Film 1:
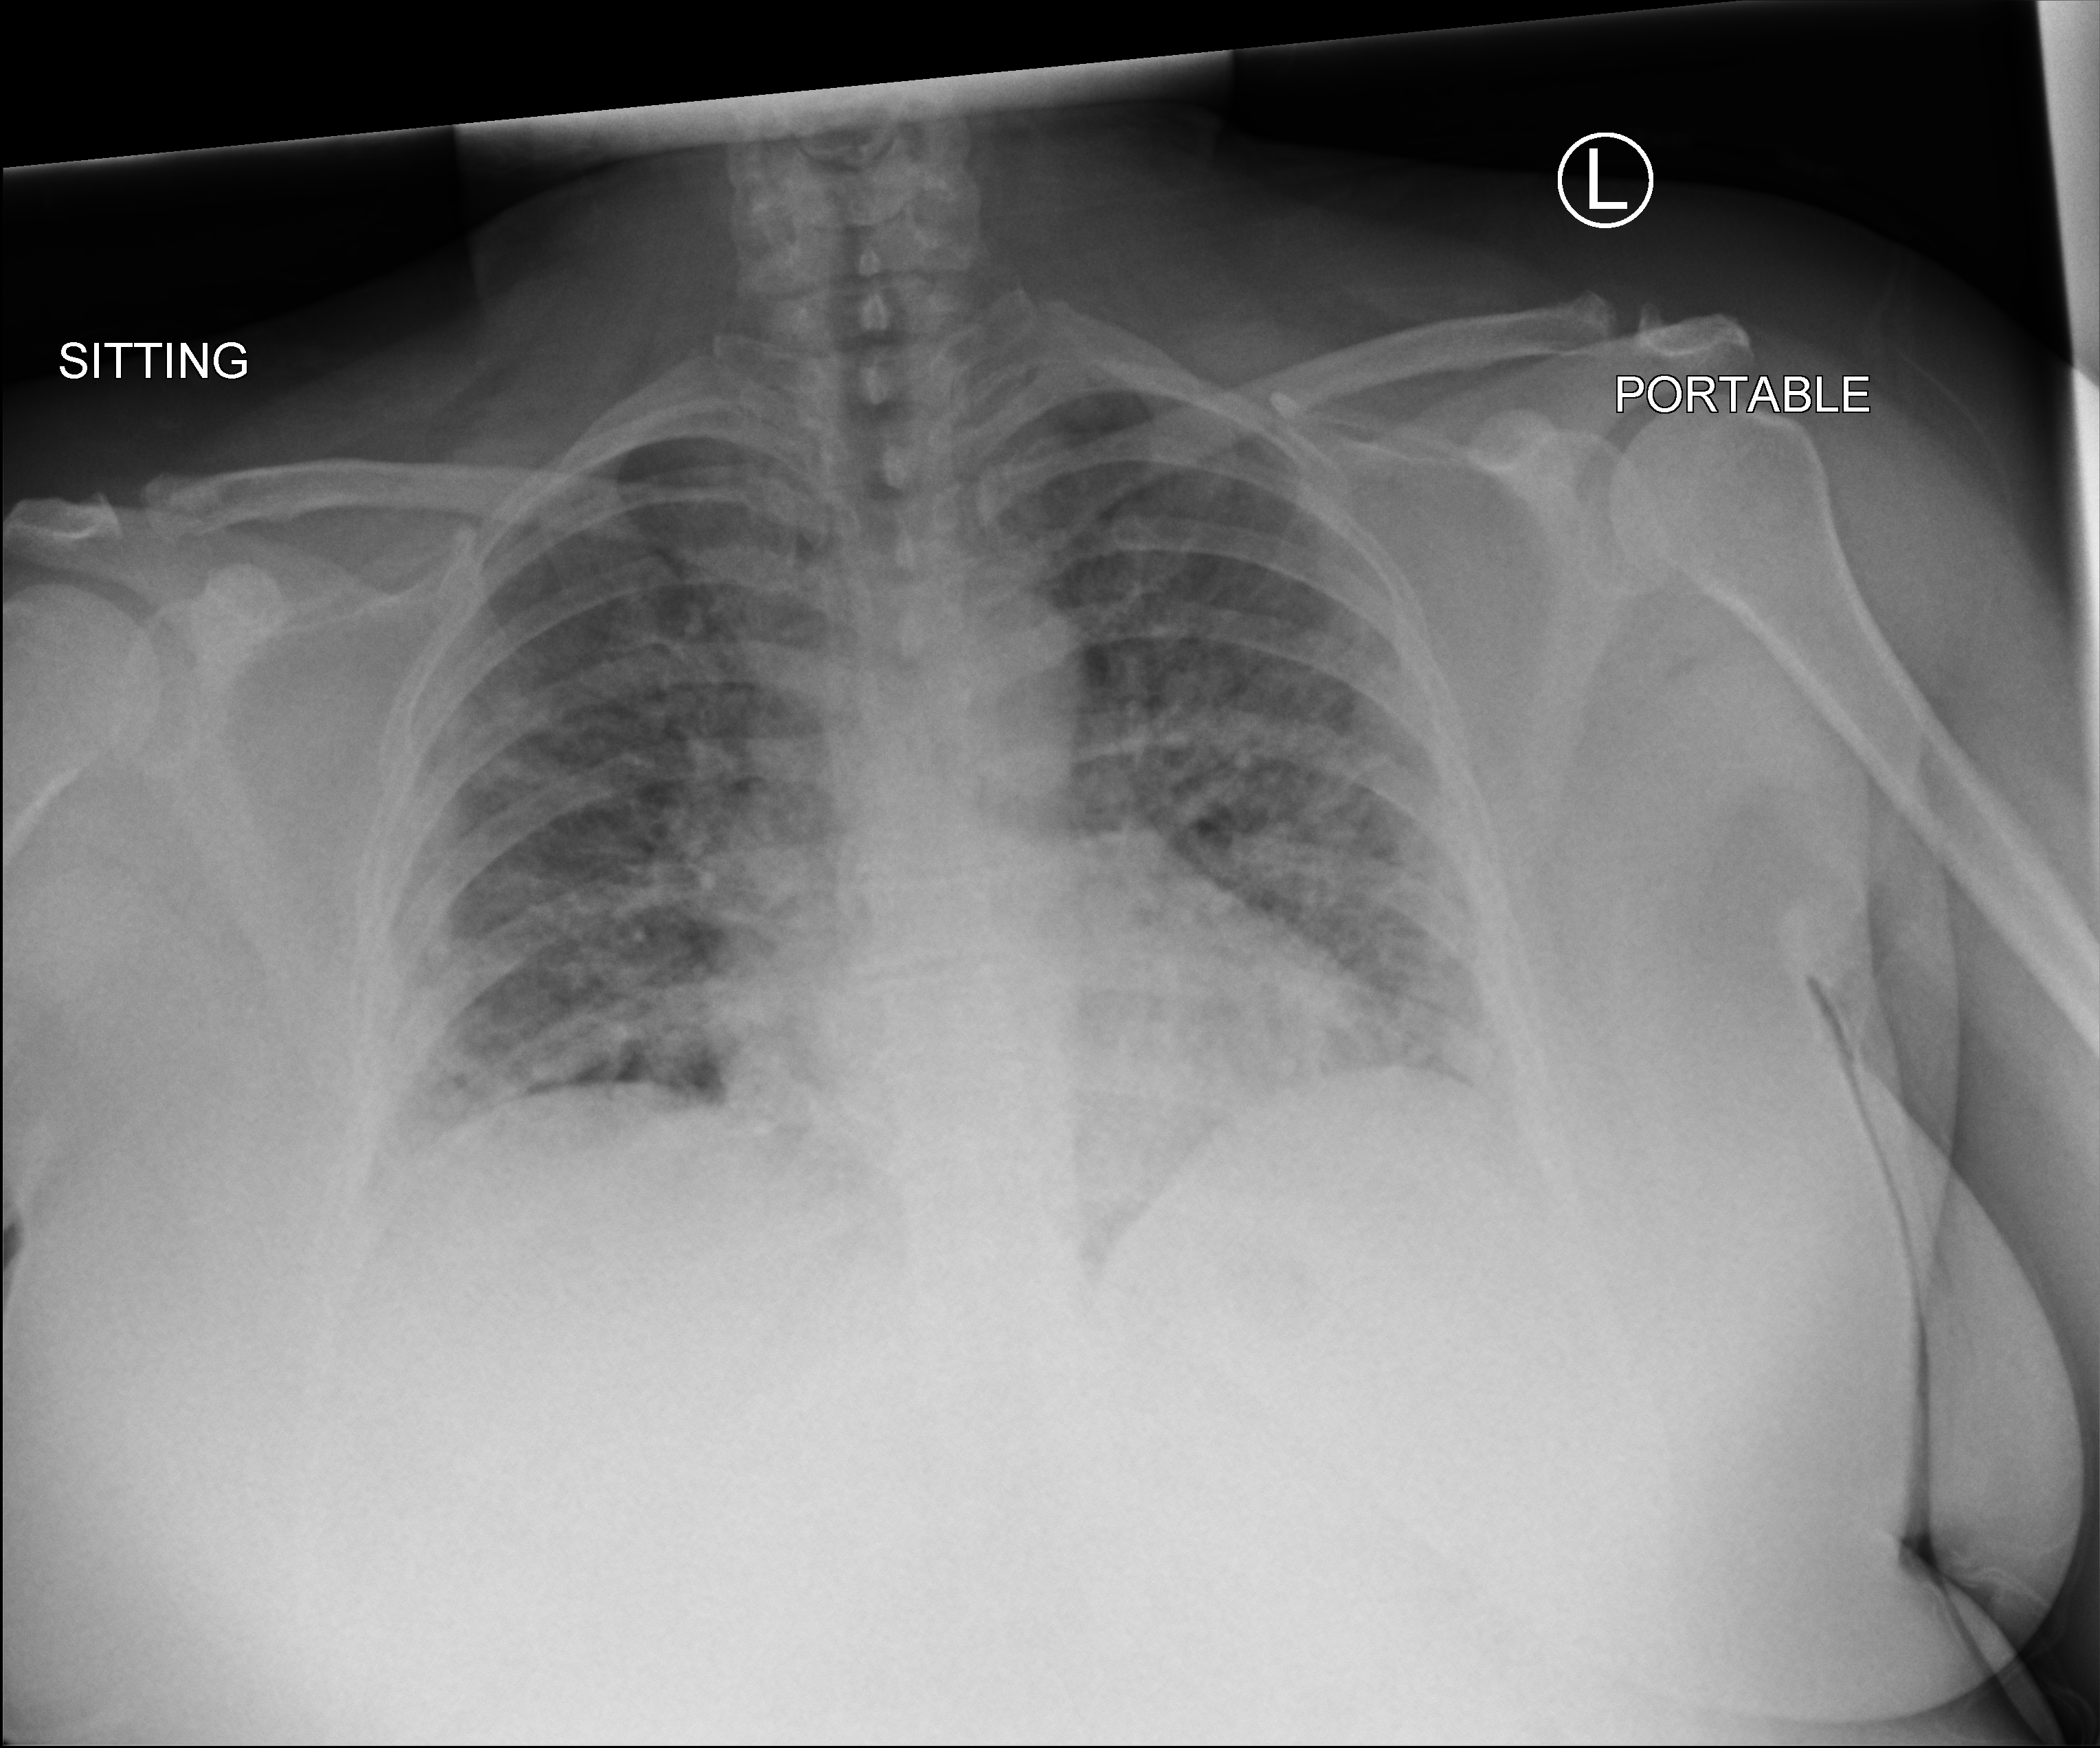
Frontal chest radiograph.
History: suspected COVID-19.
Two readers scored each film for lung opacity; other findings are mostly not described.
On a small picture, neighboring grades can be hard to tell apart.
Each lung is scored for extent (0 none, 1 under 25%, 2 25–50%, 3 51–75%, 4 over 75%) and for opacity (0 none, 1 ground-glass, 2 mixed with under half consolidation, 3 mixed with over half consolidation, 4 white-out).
Reader 1: extent right 3, left 3 (total 6); opacity right 1, left 1 (total 2).
Reader 2: extent right 4, left 4 (total 8); opacity right 1, left 2 (total 3).
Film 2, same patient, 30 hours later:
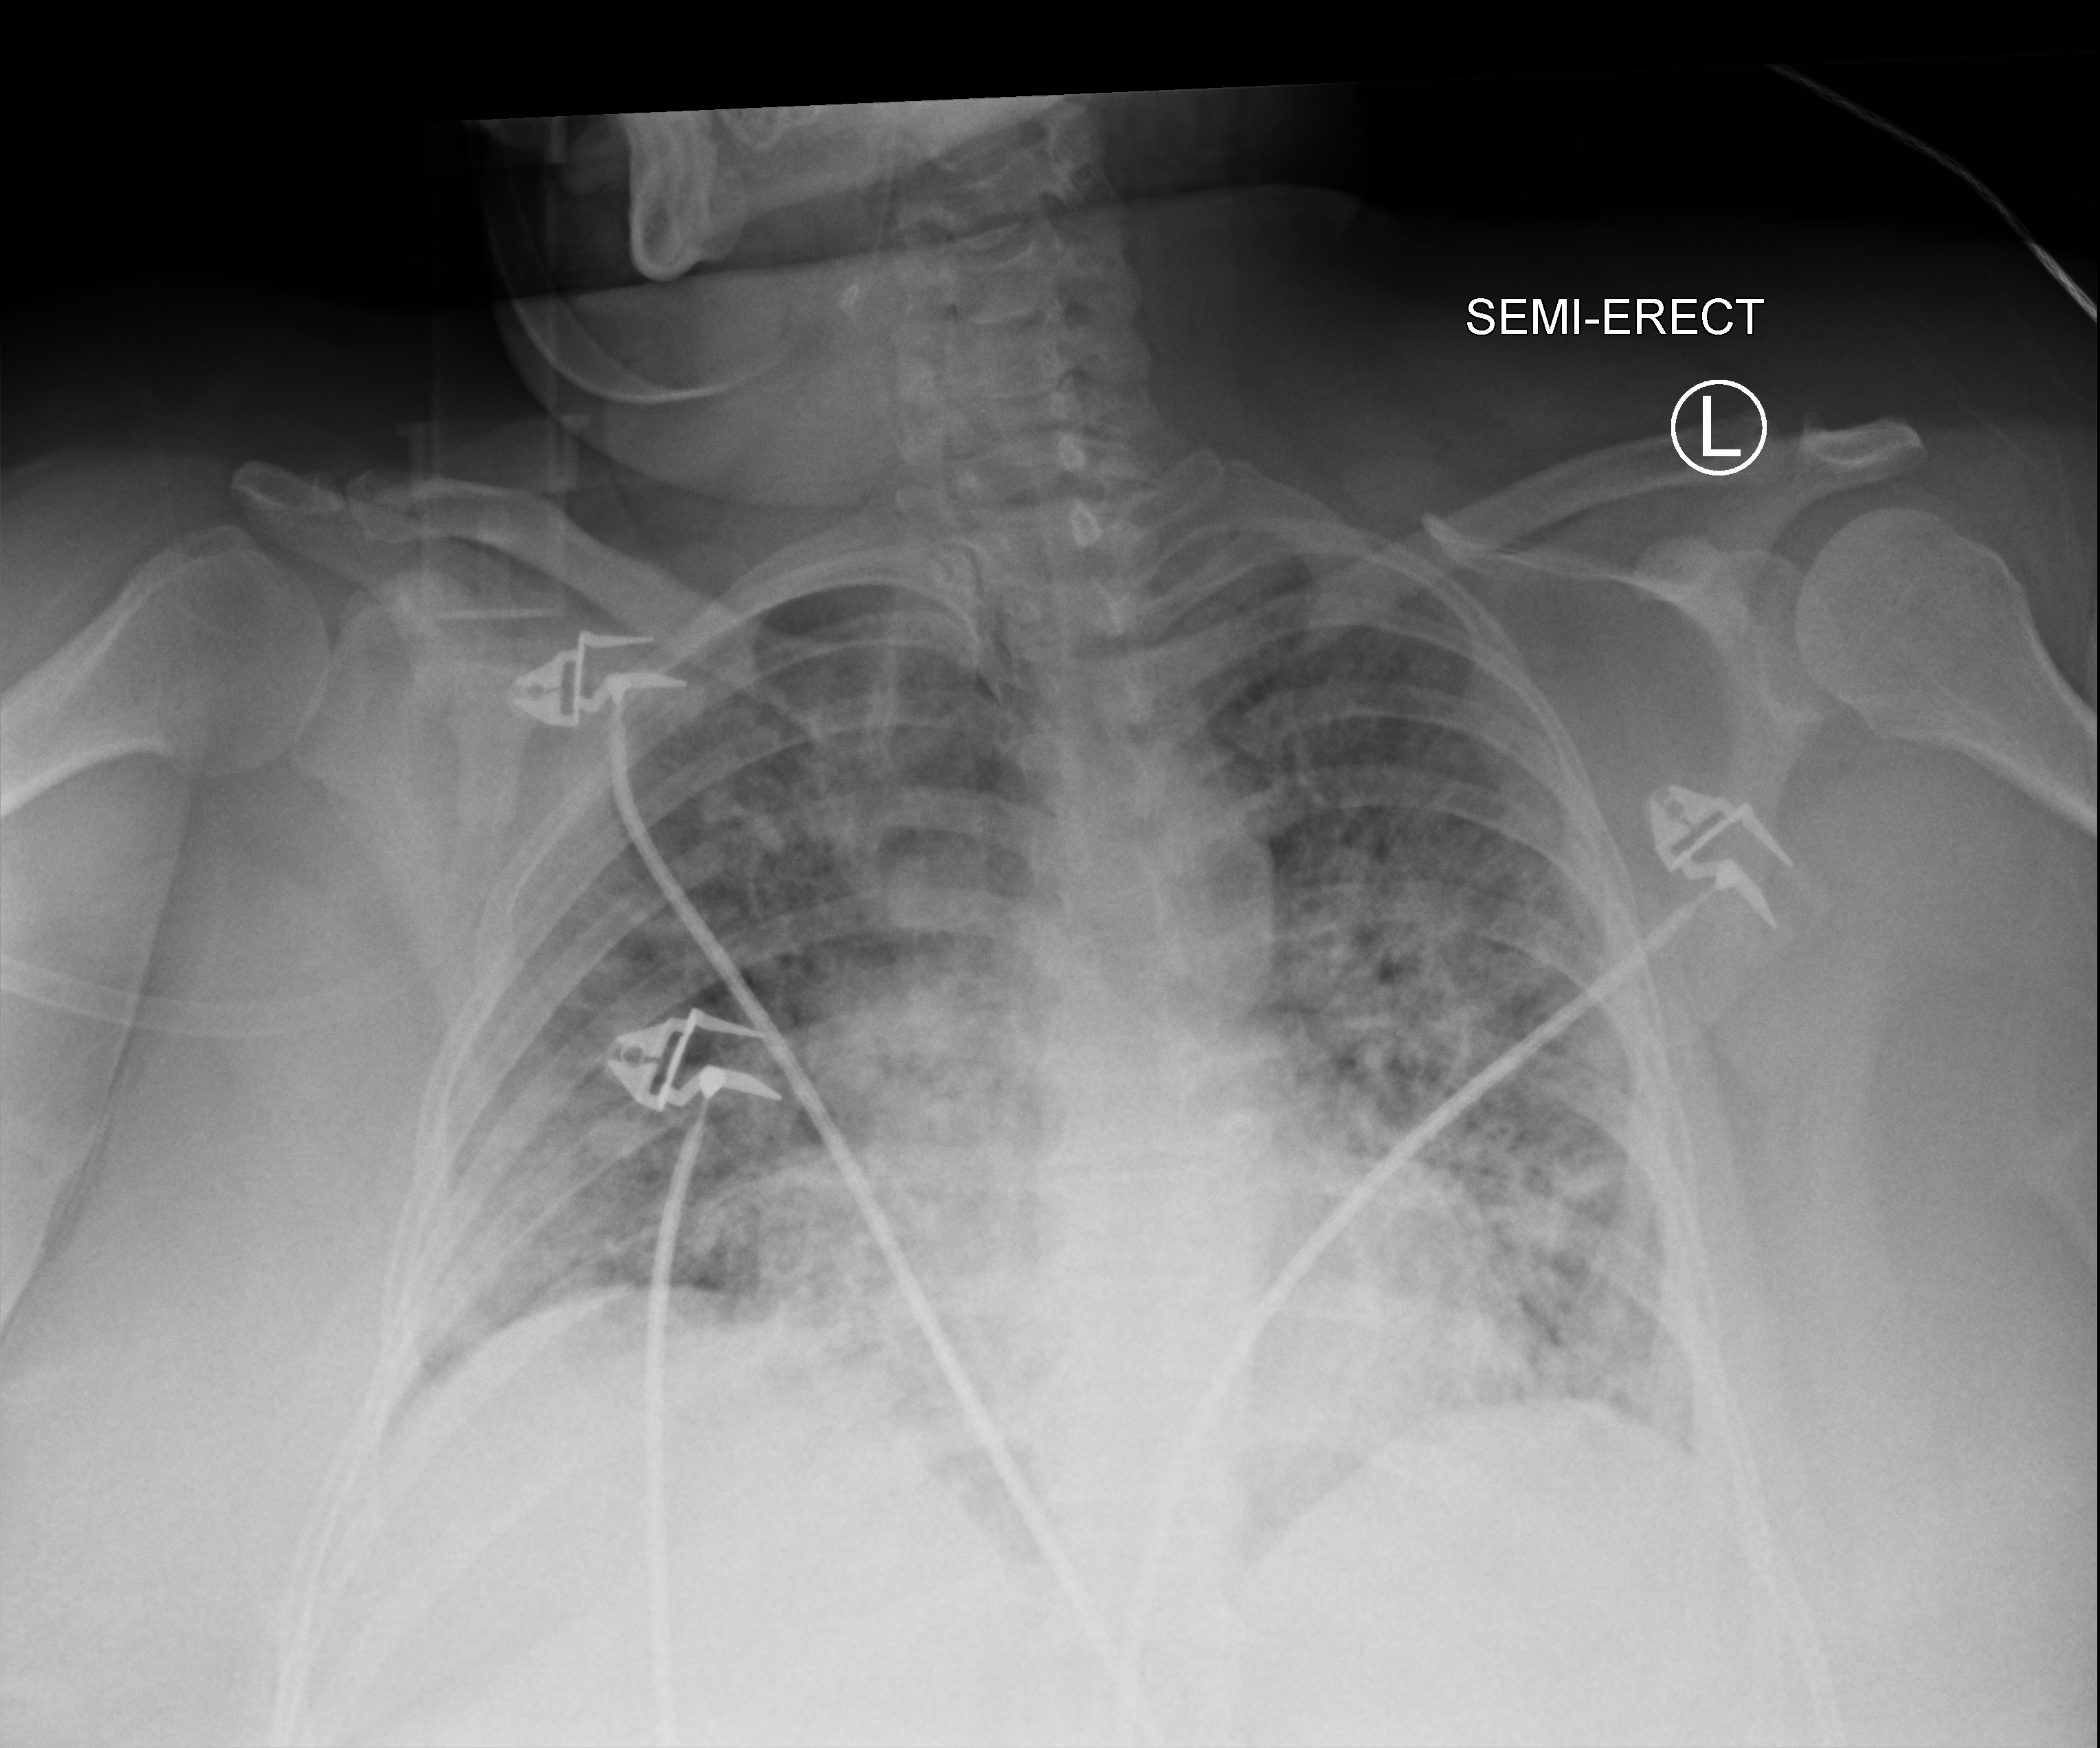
Reader 1: extent right 3, left 4 (total 7); opacity right 1, left 1 (total 2).
Reader 2: extent right 4, left 4 (total 8); opacity right 2, left 2 (total 4).
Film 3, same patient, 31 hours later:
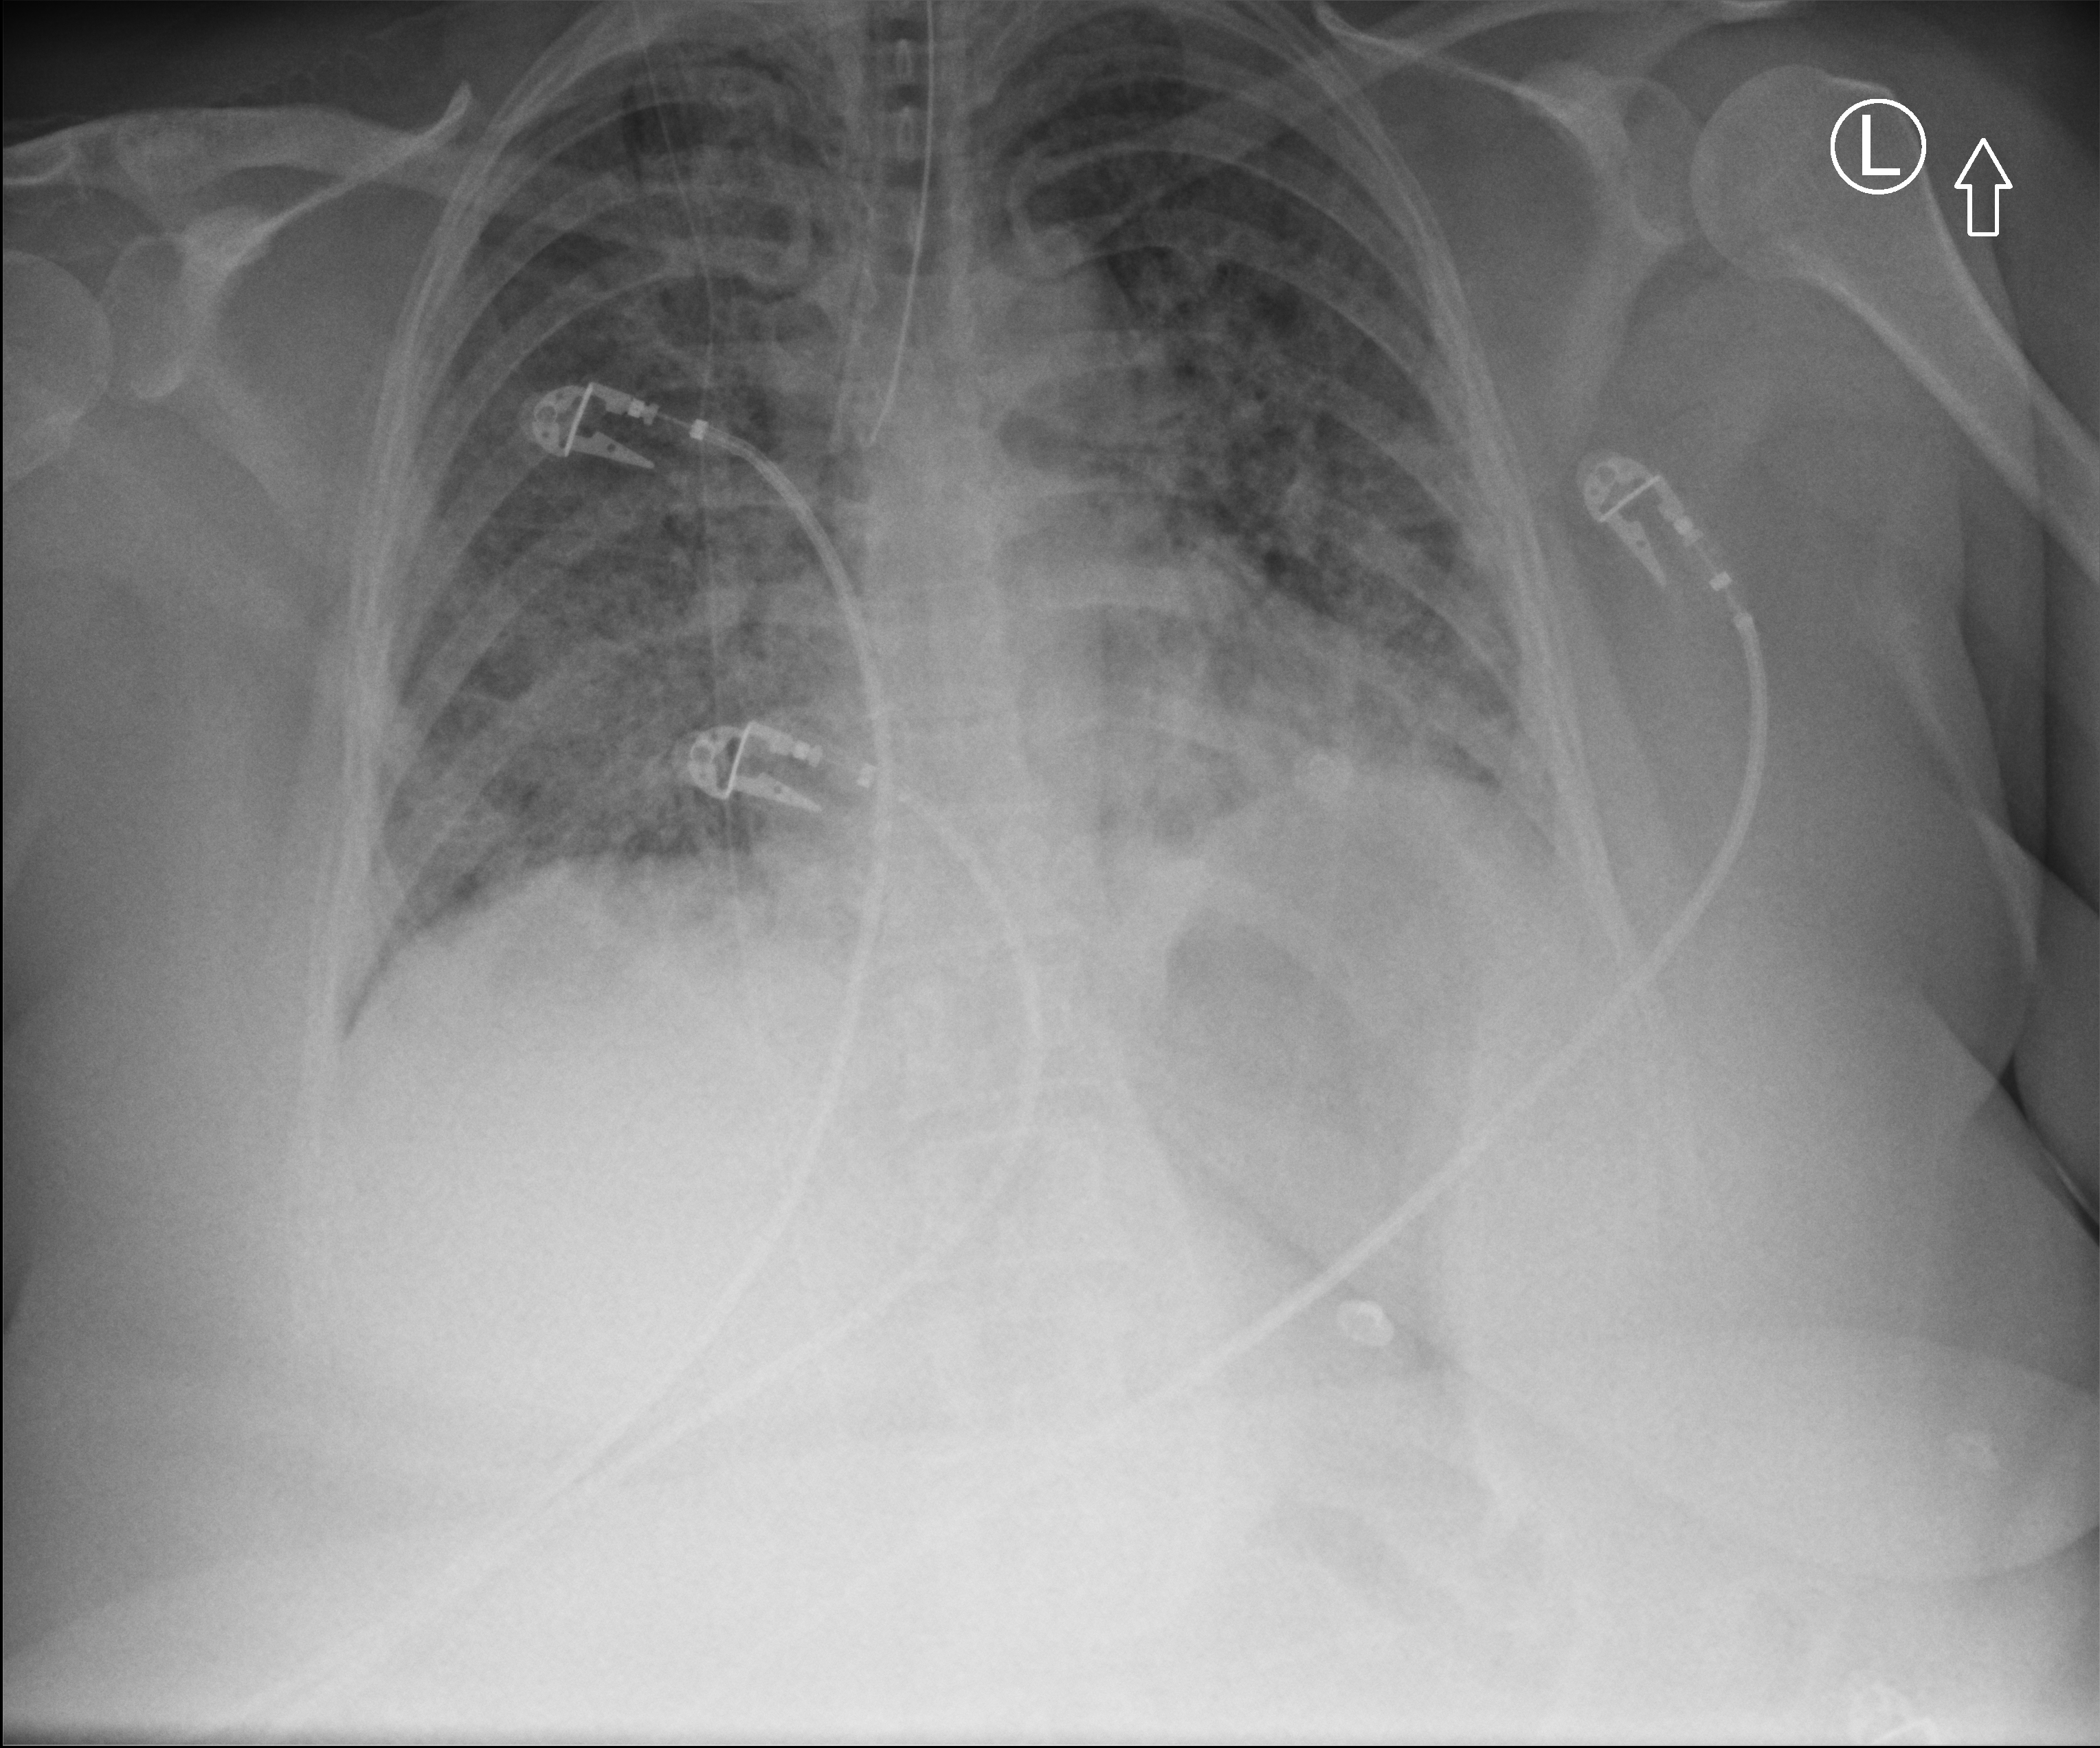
Reader 1: extent right 4, left 4 (total 8); opacity right 1, left 1 (total 2).
Reader 2: extent right 4, left 3 (total 7); opacity right 1, left 2 (total 3).
From the first film to the last, mean total extent rose from 7 to 7.5 of 8.